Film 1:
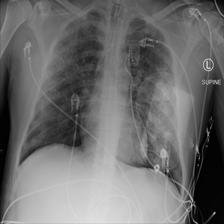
Frontal chest radiograph.
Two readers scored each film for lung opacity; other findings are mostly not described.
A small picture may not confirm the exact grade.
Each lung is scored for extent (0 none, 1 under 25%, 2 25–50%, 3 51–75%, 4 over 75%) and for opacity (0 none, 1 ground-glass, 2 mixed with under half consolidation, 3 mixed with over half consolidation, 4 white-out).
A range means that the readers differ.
Right lung extent 3, opacity 2; left lung extent 3, opacity 3. Mean totals: extent 6 of 8, opacity 5 of 8.
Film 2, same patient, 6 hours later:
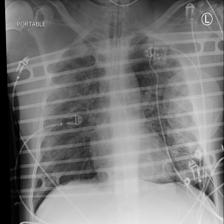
Right lung extent 3, opacity 2; left lung extent 3, opacity 3. Mean totals: extent 6 of 8, opacity 5 of 8.
Mean total extent is 6 of 8 on both the first and the last film.